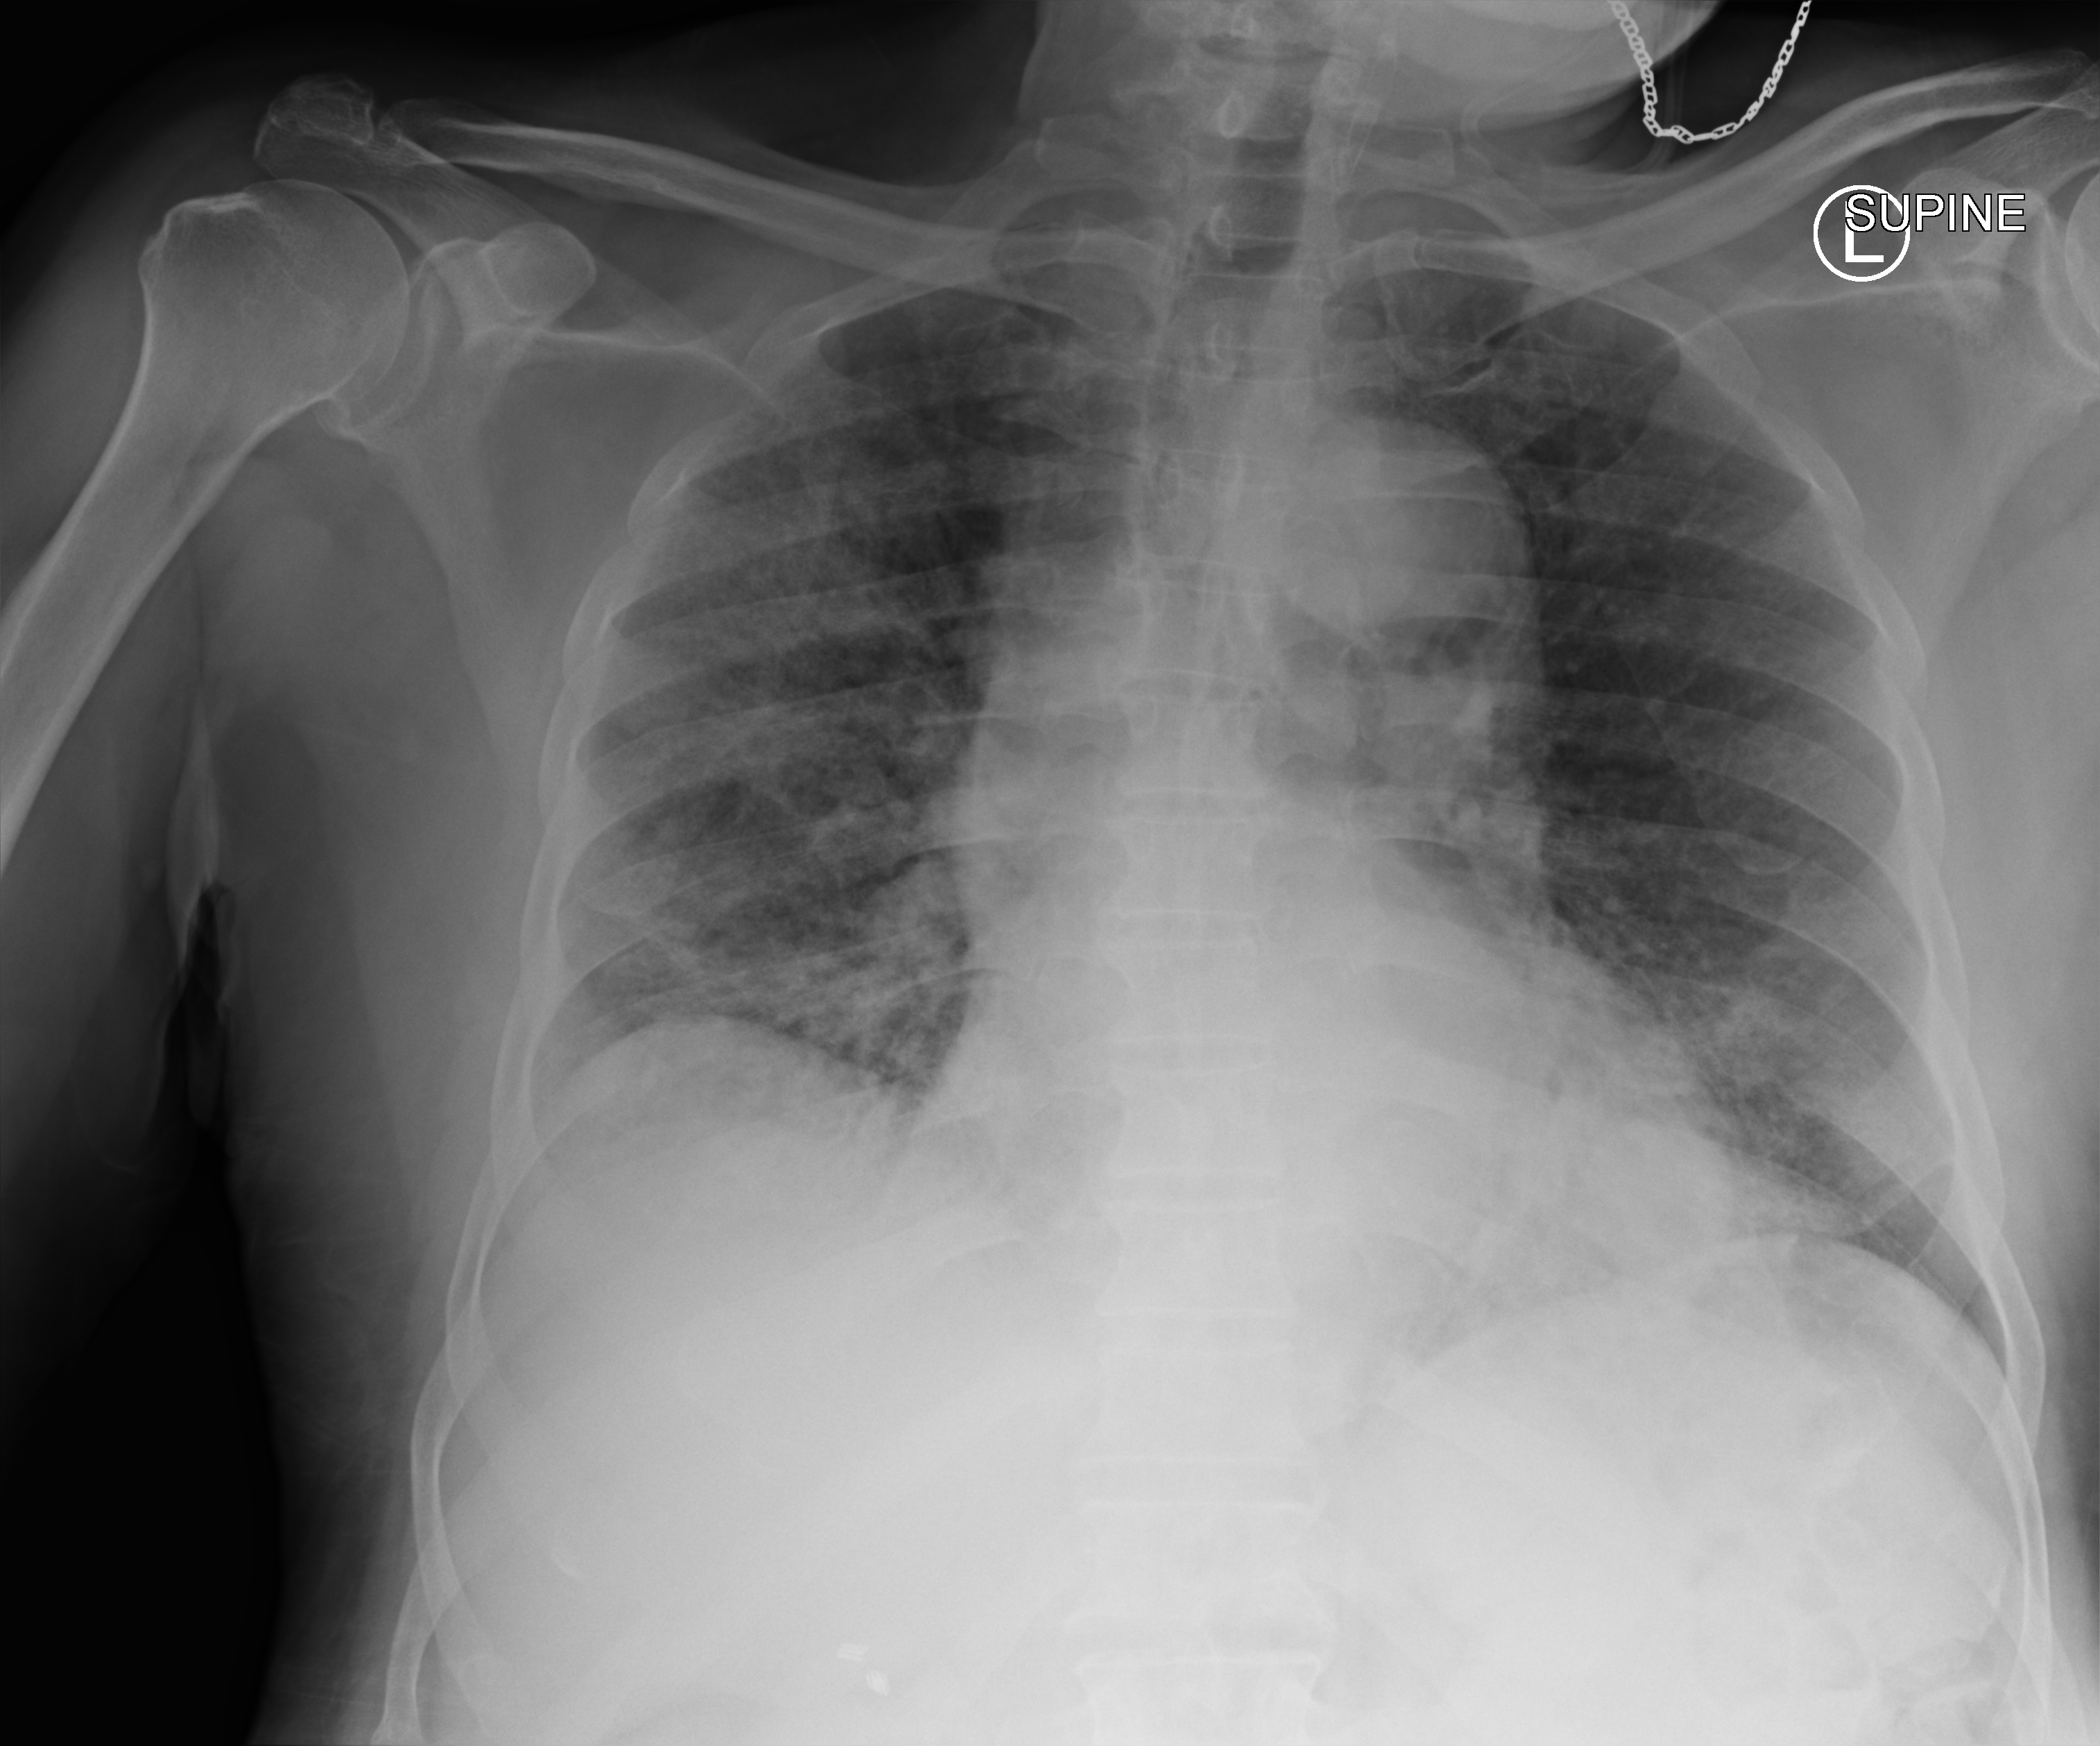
Frontal chest radiograph.
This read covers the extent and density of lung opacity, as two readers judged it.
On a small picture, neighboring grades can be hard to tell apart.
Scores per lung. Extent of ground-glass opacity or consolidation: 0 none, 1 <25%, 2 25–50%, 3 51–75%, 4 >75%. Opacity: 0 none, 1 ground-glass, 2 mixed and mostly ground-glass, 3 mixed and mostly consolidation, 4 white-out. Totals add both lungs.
Reader 1: extent right 3, left 2 (total 5); opacity right 2, left 3 (total 5).
Reader 2: extent right 3, left 1 (total 4); opacity right 2, left 2 (total 4).